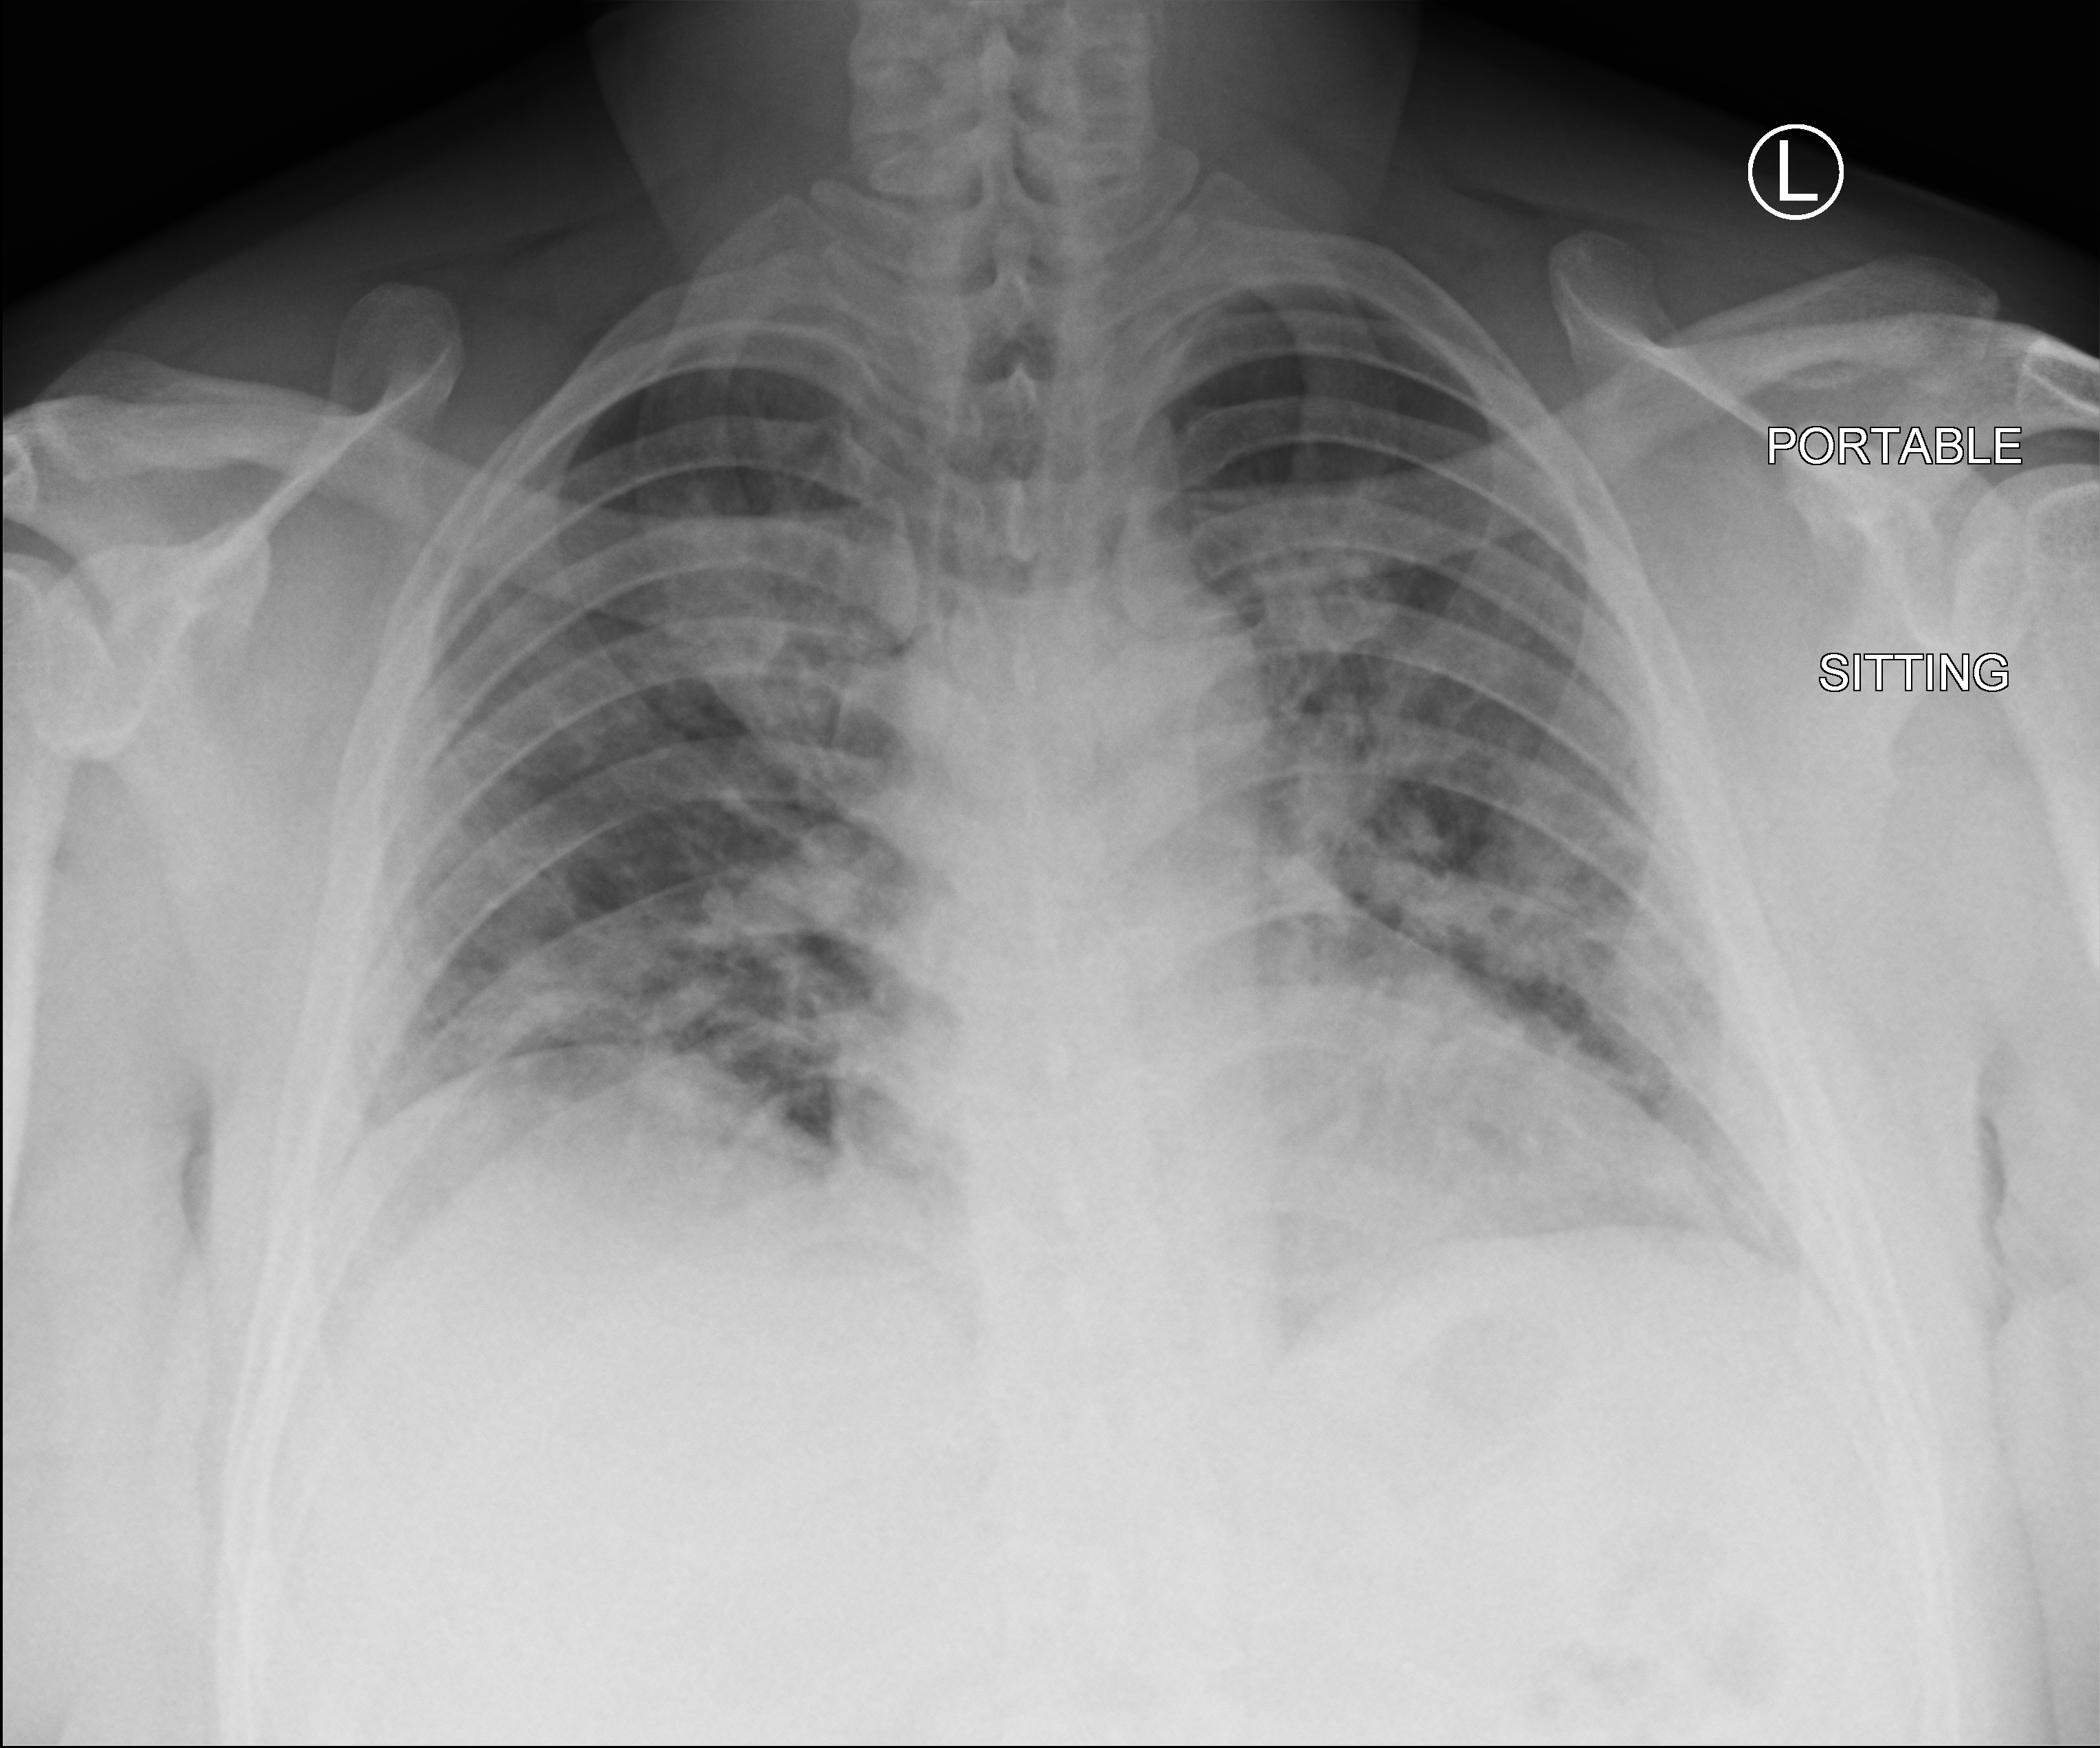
Chest X-ray, frontal view.
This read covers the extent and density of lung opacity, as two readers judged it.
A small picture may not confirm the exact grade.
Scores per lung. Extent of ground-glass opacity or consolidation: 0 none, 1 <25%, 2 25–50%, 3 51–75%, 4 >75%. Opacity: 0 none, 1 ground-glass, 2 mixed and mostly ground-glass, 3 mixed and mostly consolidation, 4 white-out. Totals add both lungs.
{"reads": [{"right_extent": 3, "right_opacity": 3, "left_extent": 3, "left_opacity": 3}, {"right_extent": 3, "right_opacity": 2, "left_extent": 3, "left_opacity": 2}]}